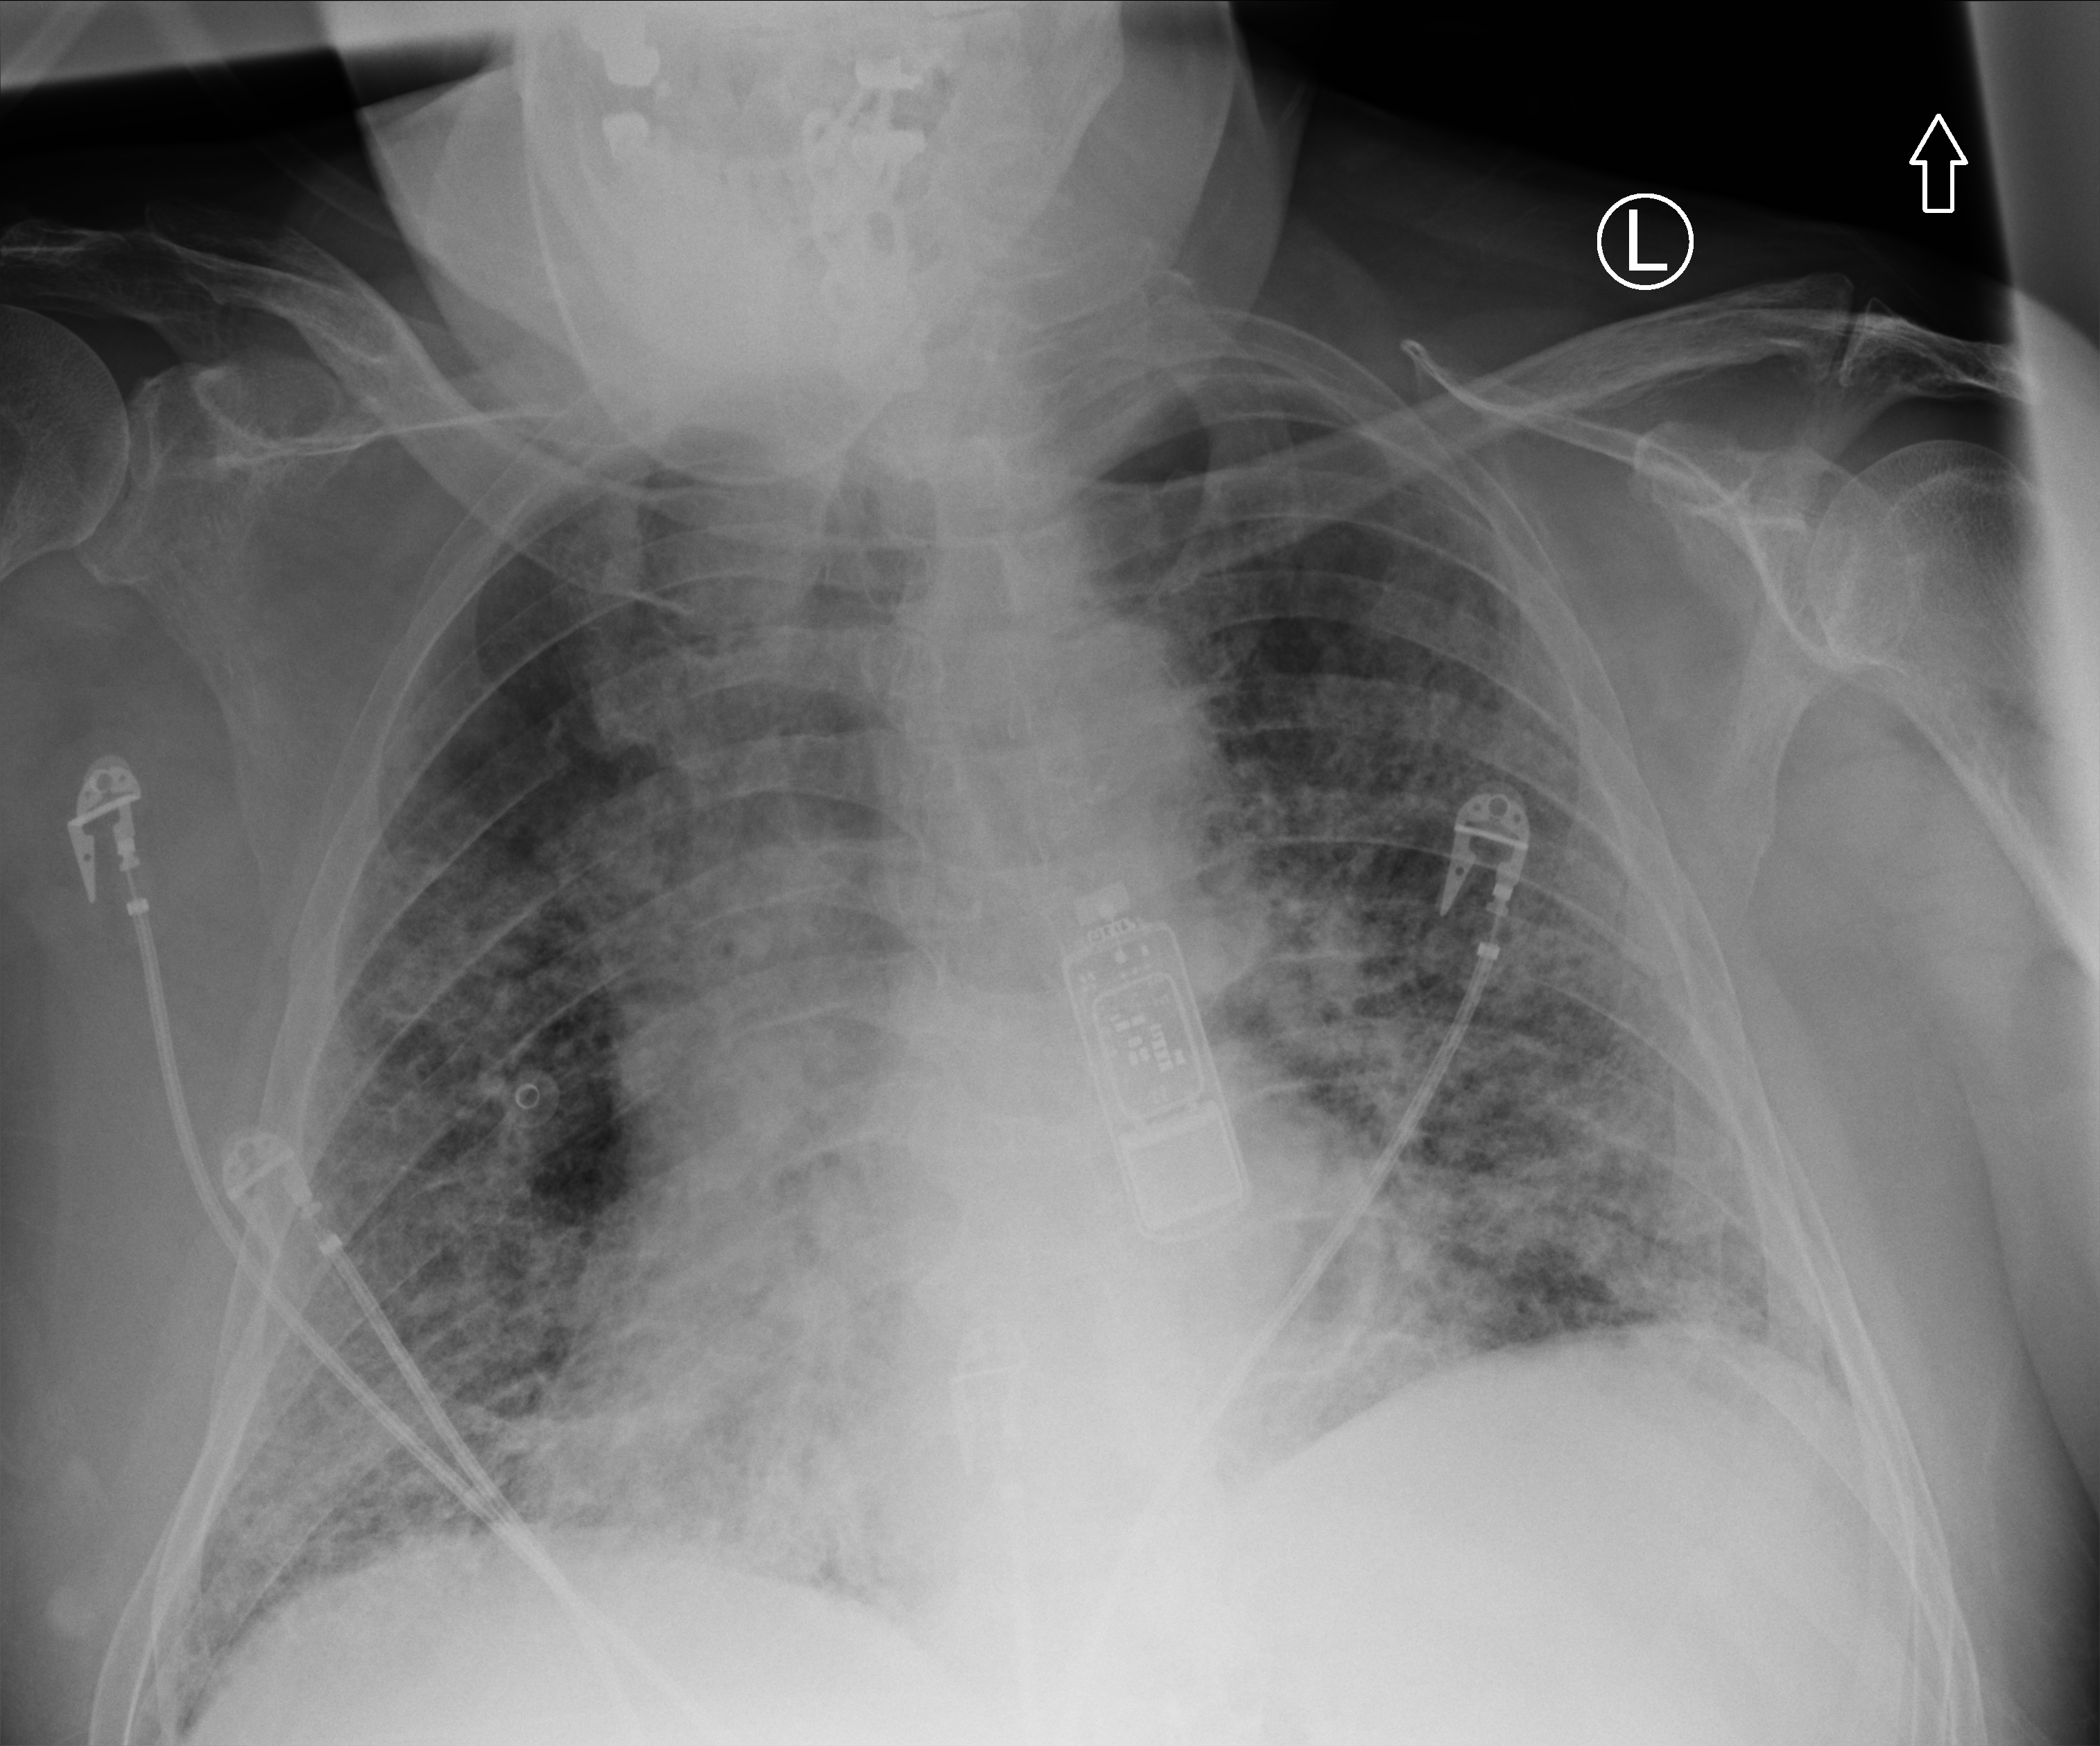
Frontal chest radiograph.
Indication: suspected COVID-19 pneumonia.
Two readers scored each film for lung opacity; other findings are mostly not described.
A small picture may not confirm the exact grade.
Right lung: mixed opacity, mostly ground-glass, involving over 75%. Left lung: mixed opacity, mostly ground-glass, involving over 75%.